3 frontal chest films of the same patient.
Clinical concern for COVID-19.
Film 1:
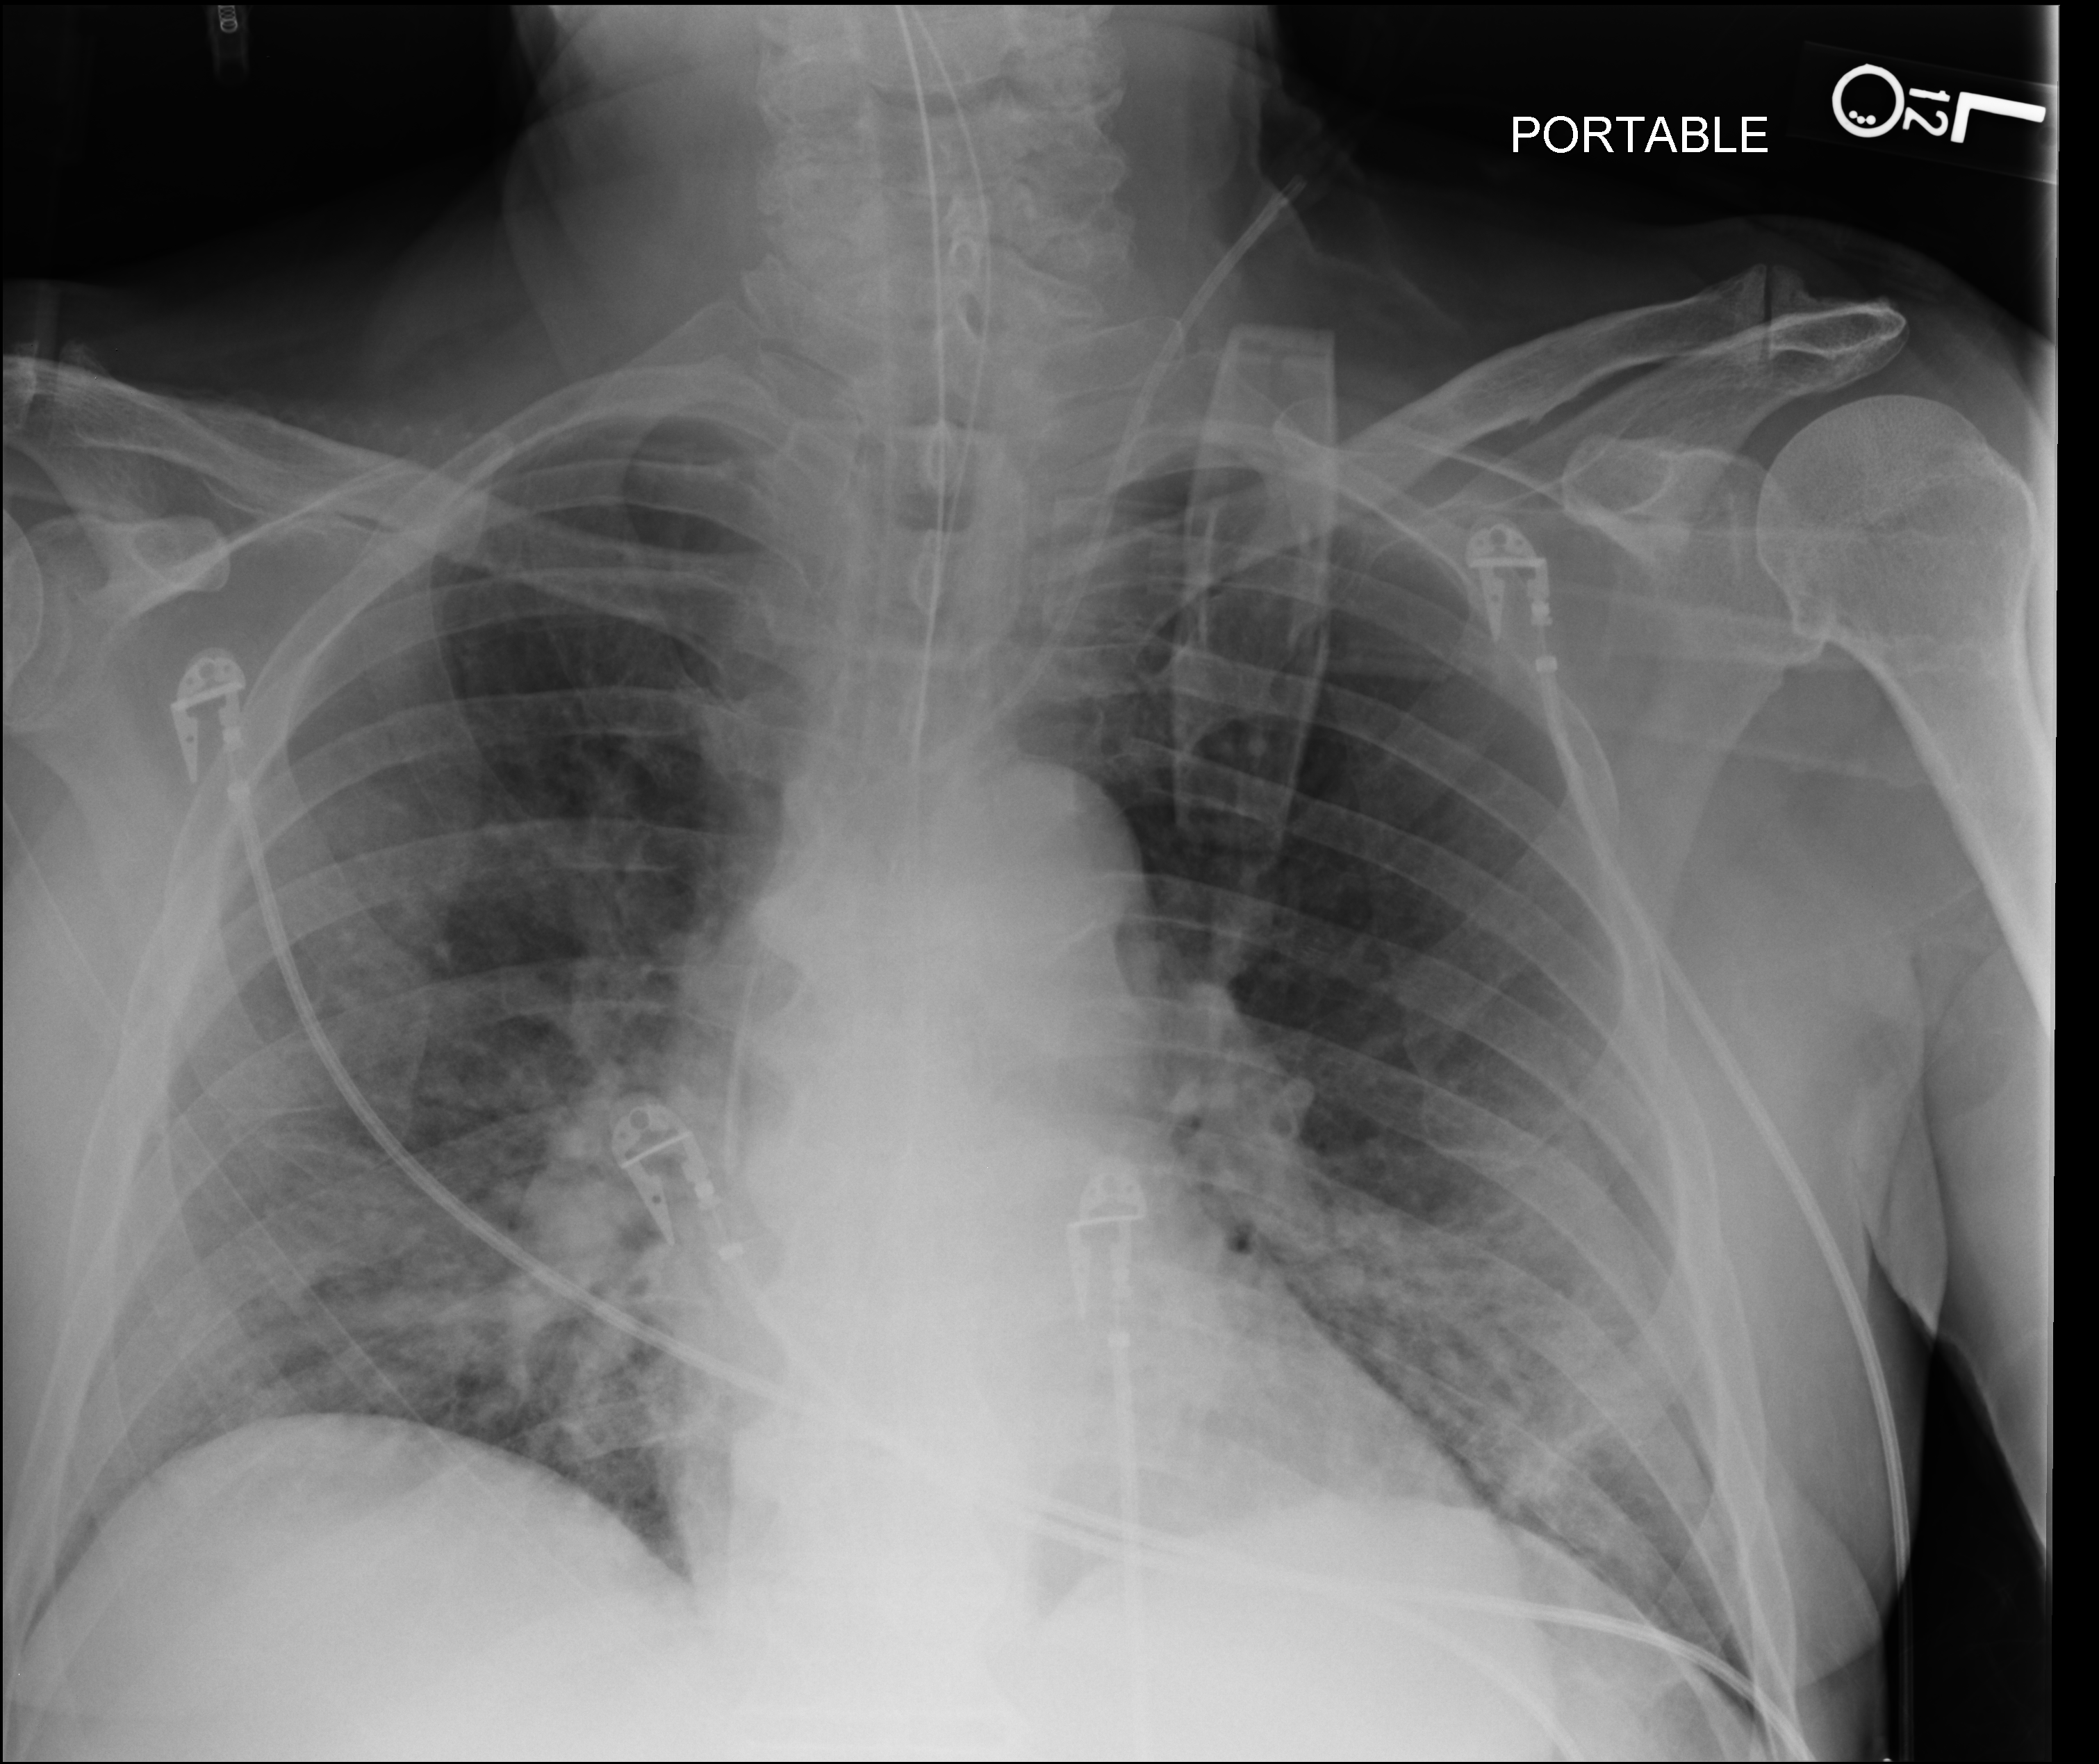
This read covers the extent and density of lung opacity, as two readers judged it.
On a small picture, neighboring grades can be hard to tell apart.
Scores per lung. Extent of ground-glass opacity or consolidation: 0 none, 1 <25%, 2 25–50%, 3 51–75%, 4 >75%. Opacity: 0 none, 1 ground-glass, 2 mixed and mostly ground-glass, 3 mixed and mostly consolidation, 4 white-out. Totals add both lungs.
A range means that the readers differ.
Right lung extent 2–3, opacity 2; left lung extent 2, opacity 2. Mean totals: extent 4.5 of 8, opacity 4 of 8.
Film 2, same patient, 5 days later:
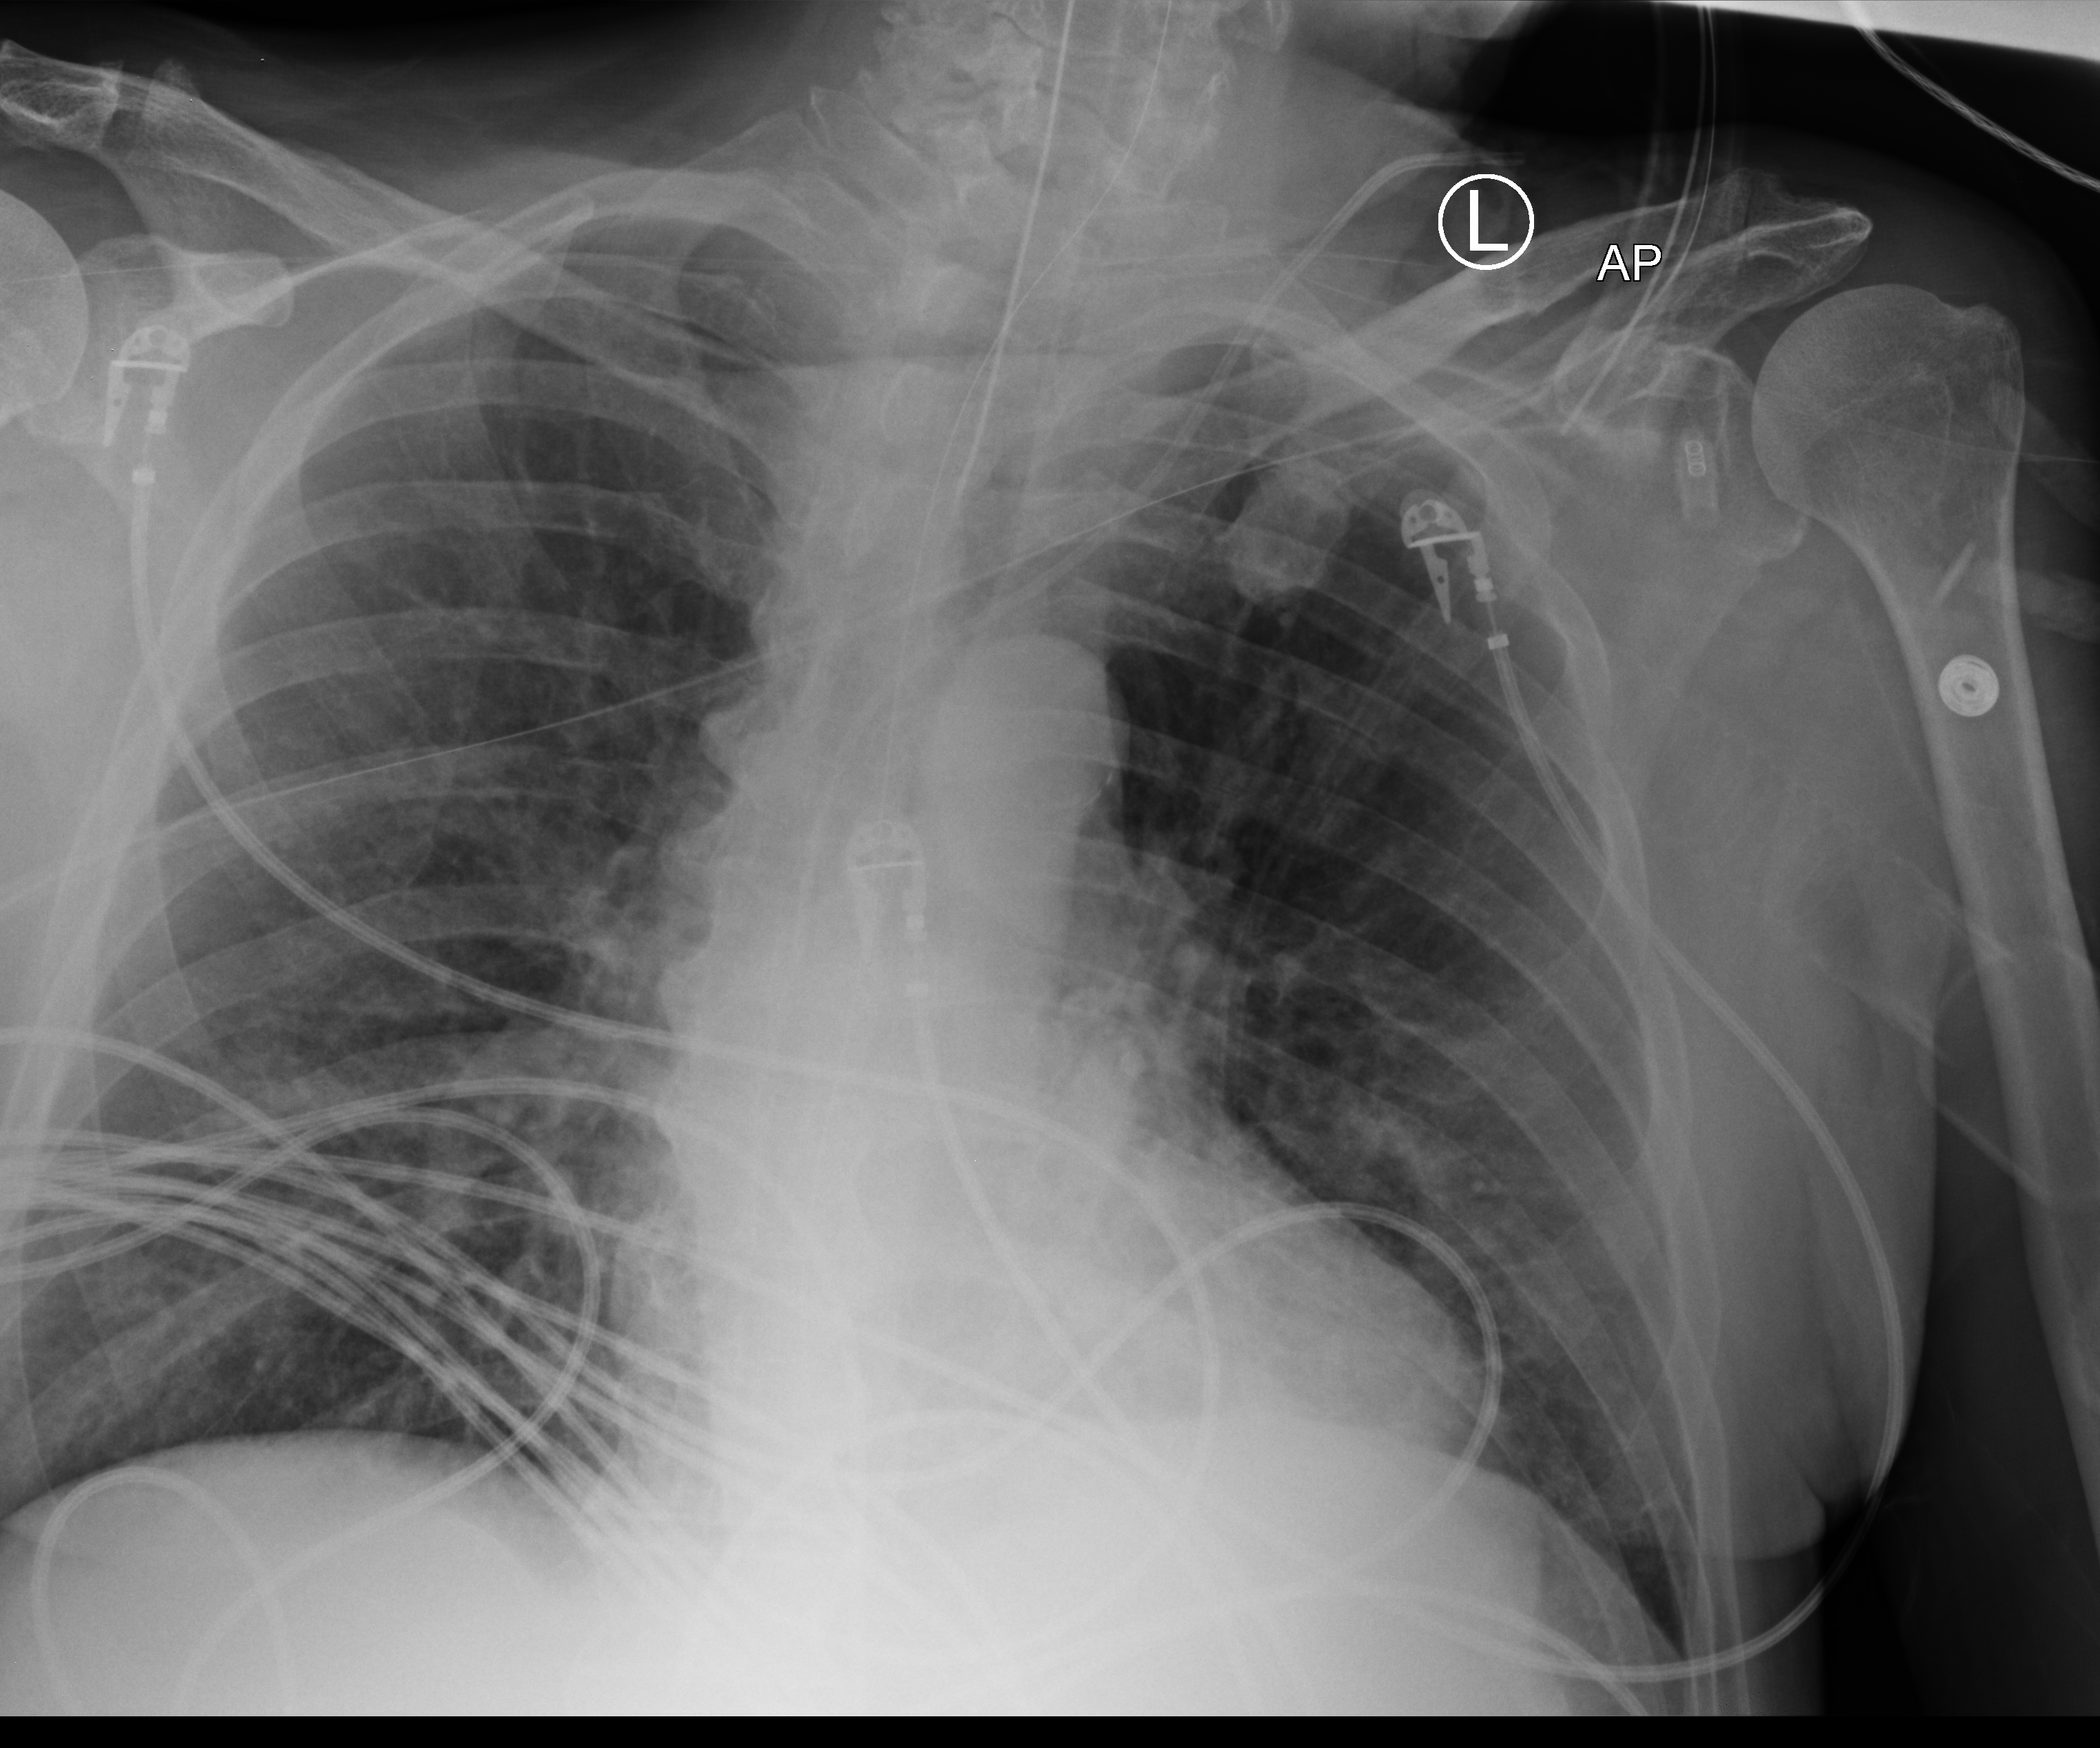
Right lung extent 0–2, opacity 0–1; left lung extent 2, opacity 1–2. Mean totals: extent 3 of 8, opacity 2 of 8.
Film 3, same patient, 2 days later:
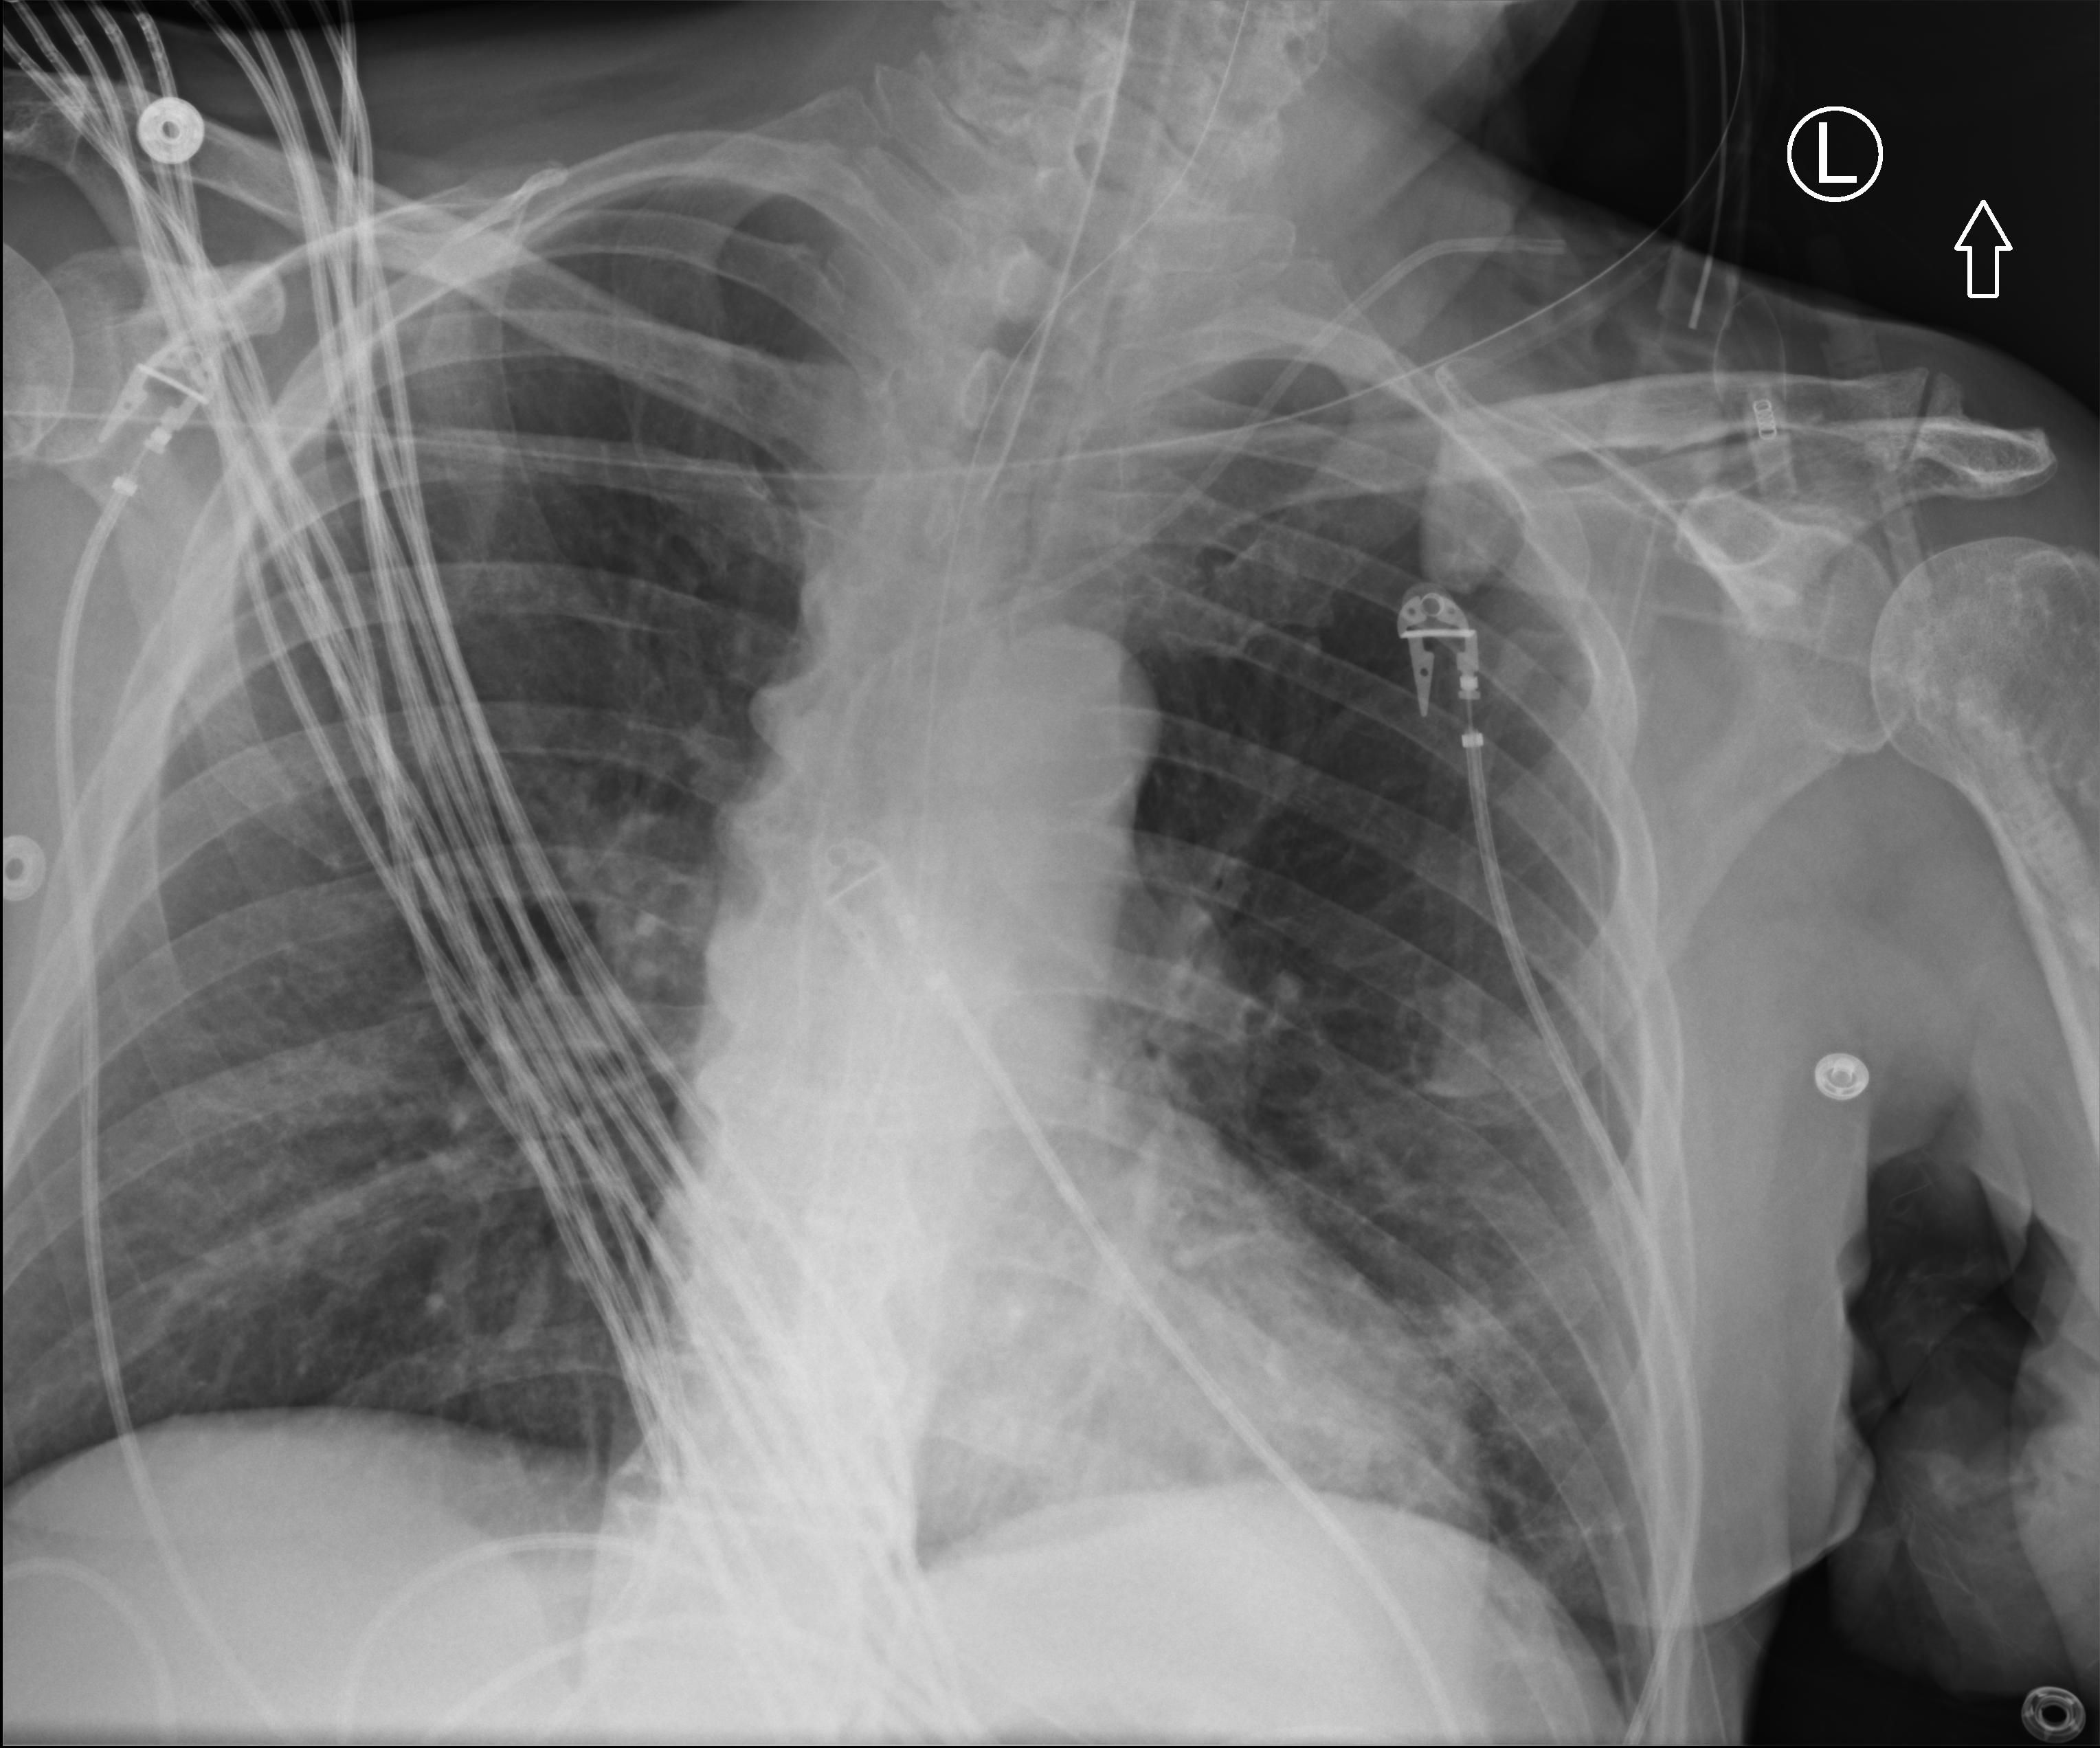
Right lung extent 0–1, opacity 0–1; left lung extent 1–2, opacity 2. Mean totals: extent 2 of 8, opacity 2.5 of 8.
Mean total extent fell from 4.5 of 8 on the first film to 2 on the last.